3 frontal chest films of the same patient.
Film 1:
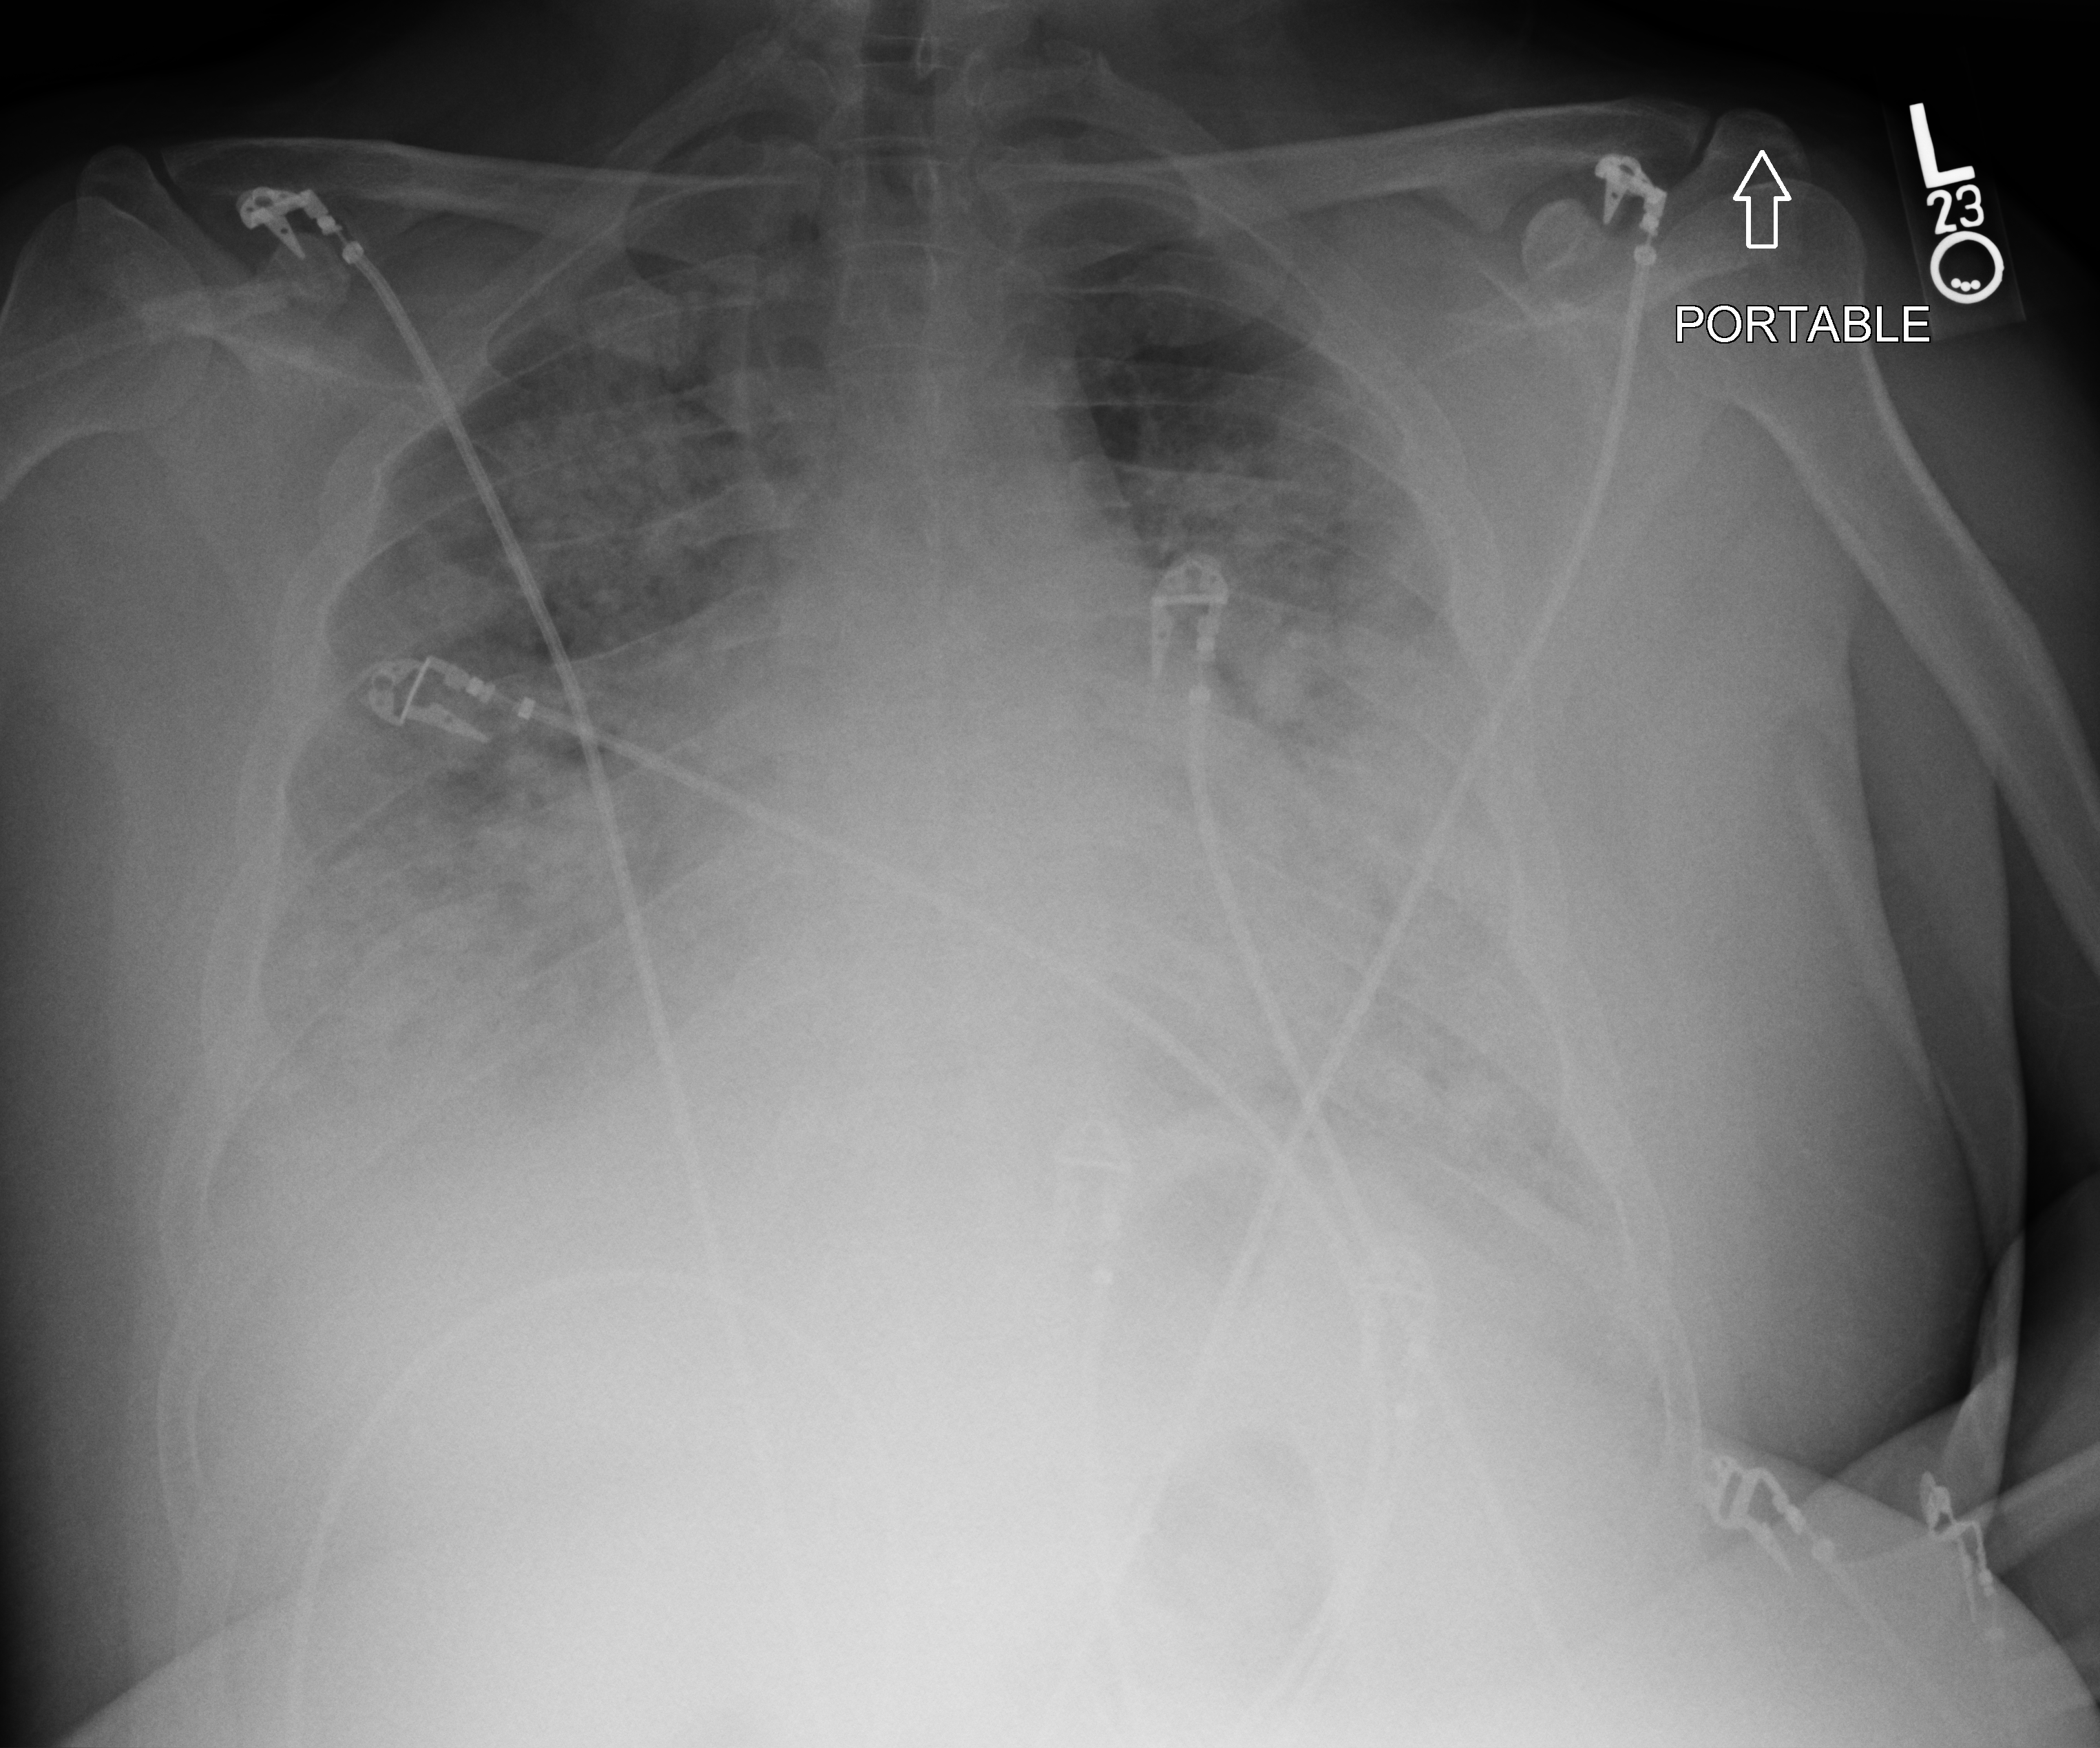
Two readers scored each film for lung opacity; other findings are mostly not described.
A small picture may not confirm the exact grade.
Right lung: the densest grade of opacity (grade 4, white-out), involving over 75%. Left lung: the densest grade of opacity (grade 4, white-out), involving 51–100% (readers differ).
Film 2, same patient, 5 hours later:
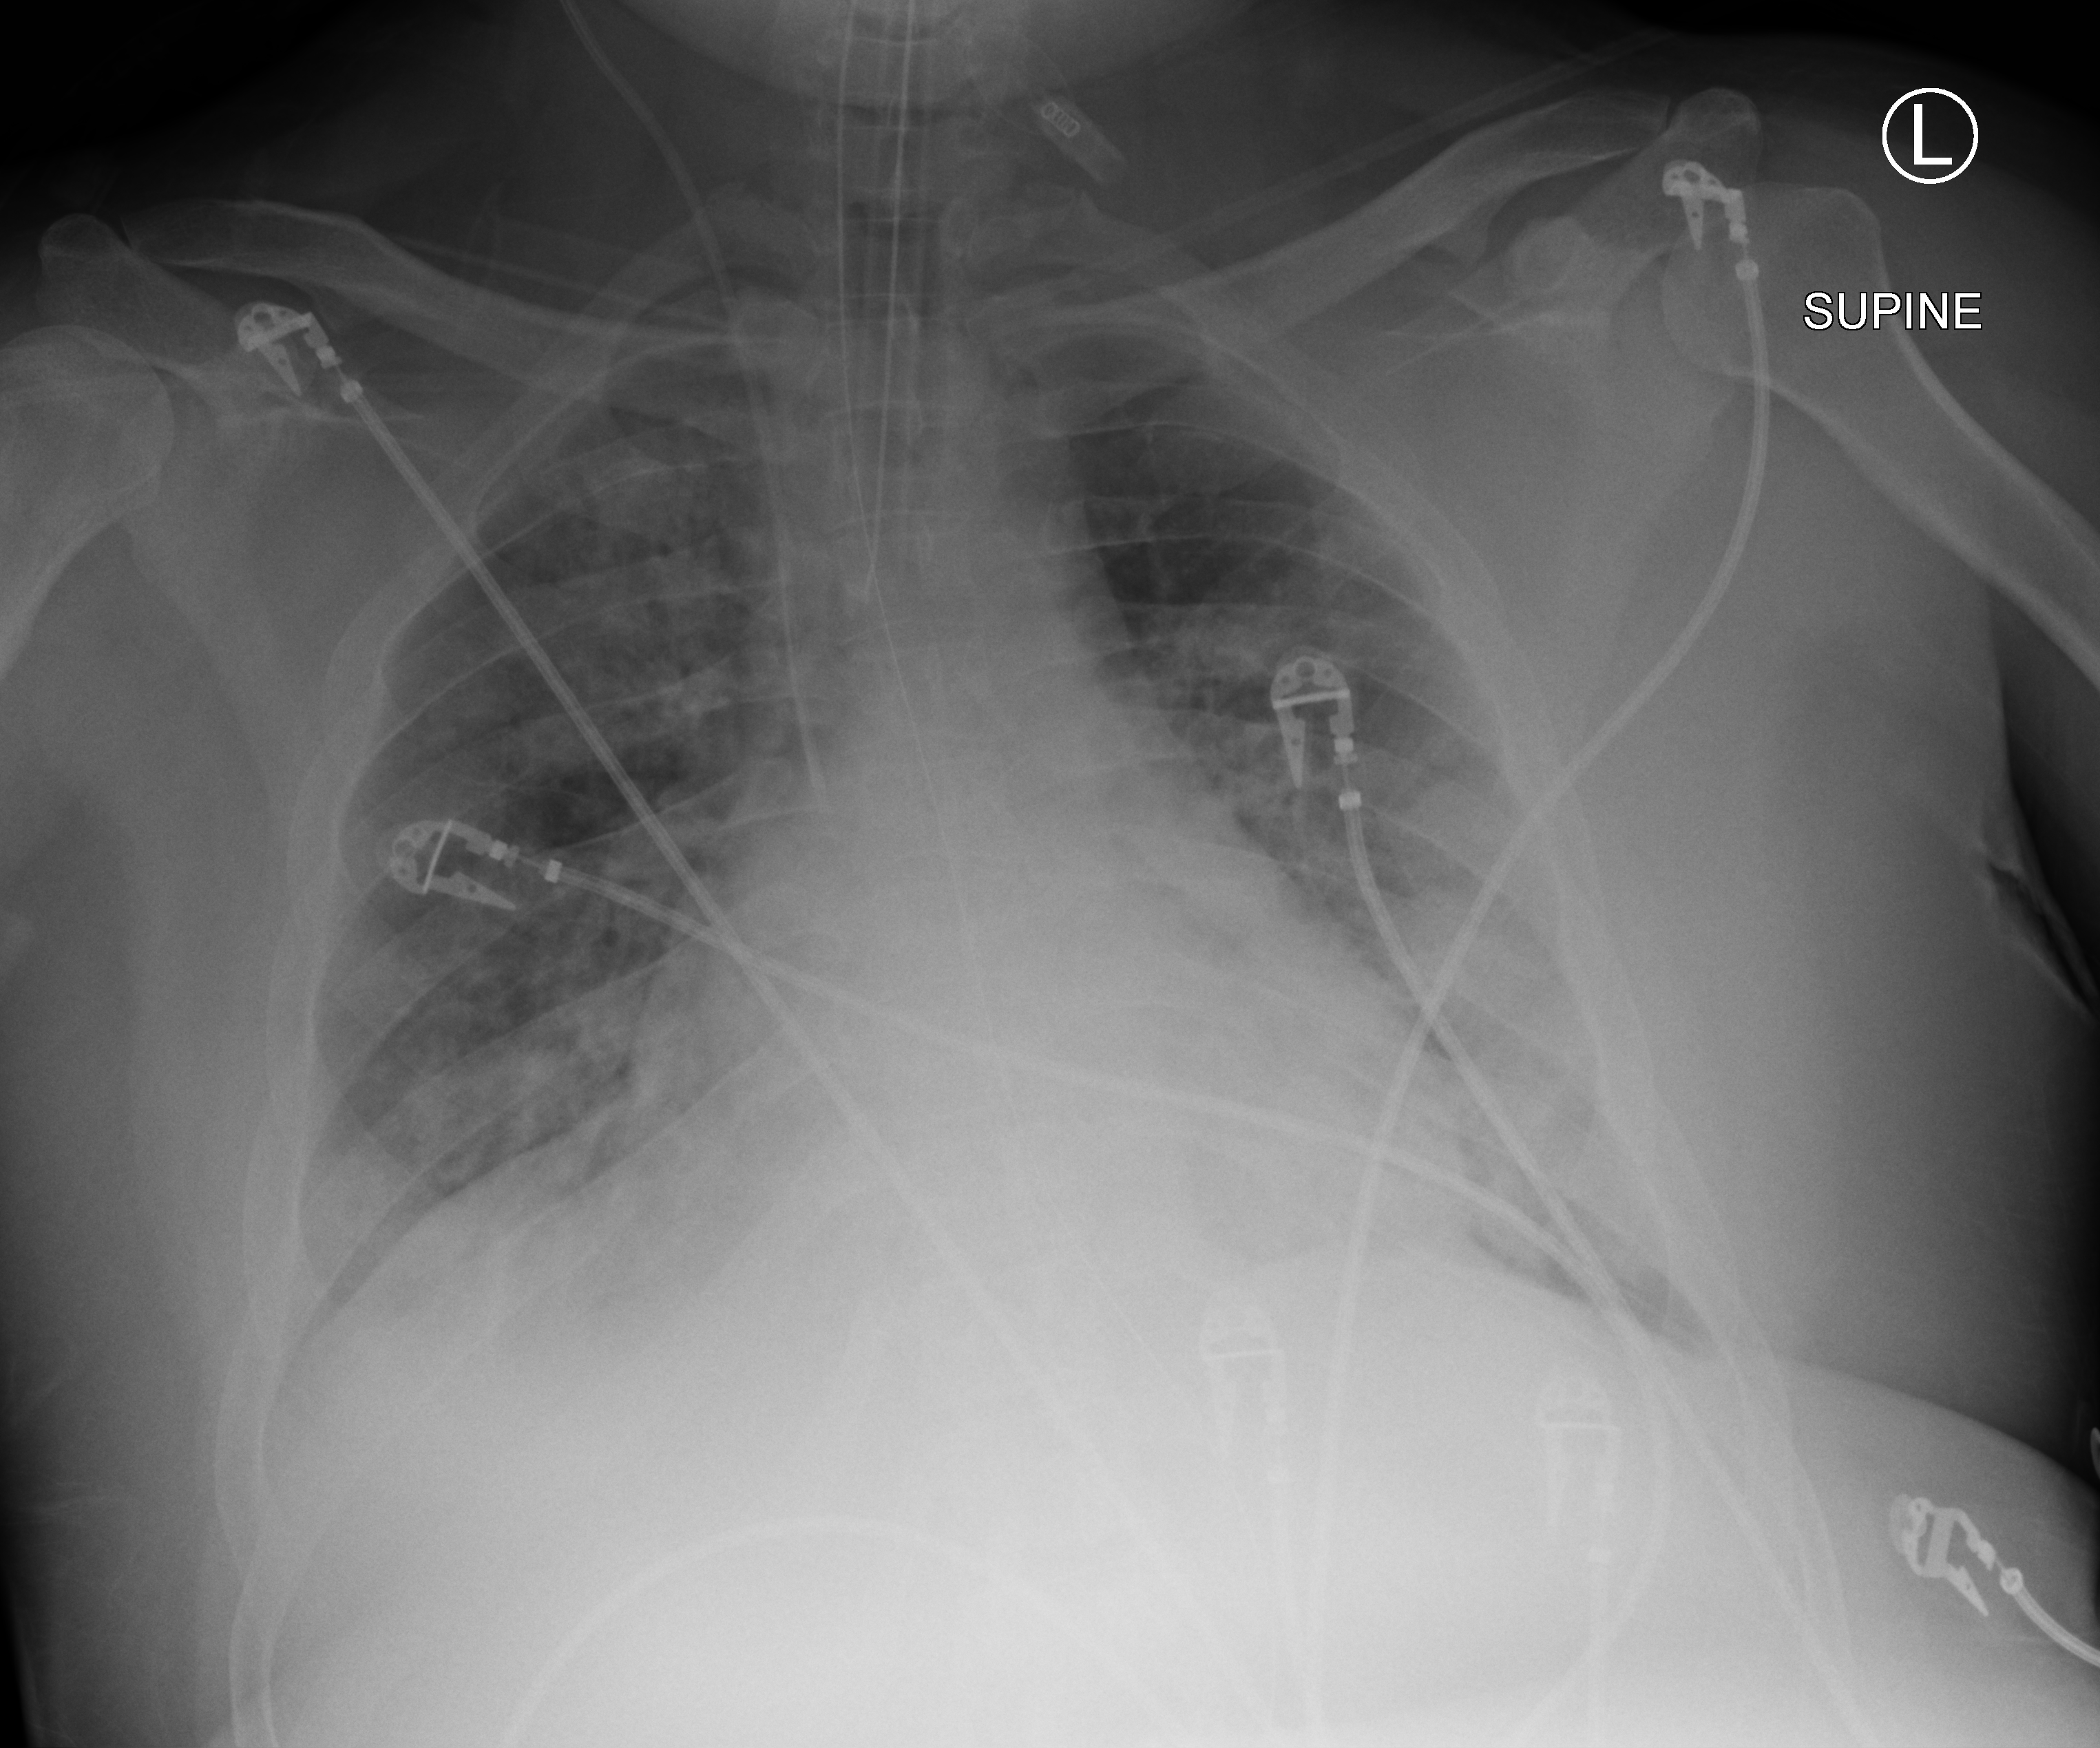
Right lung: mixed opacity, mostly consolidation, involving 51–100% (readers differ). Left lung: mixed opacity, mostly consolidation, involving 51–100% (readers differ).
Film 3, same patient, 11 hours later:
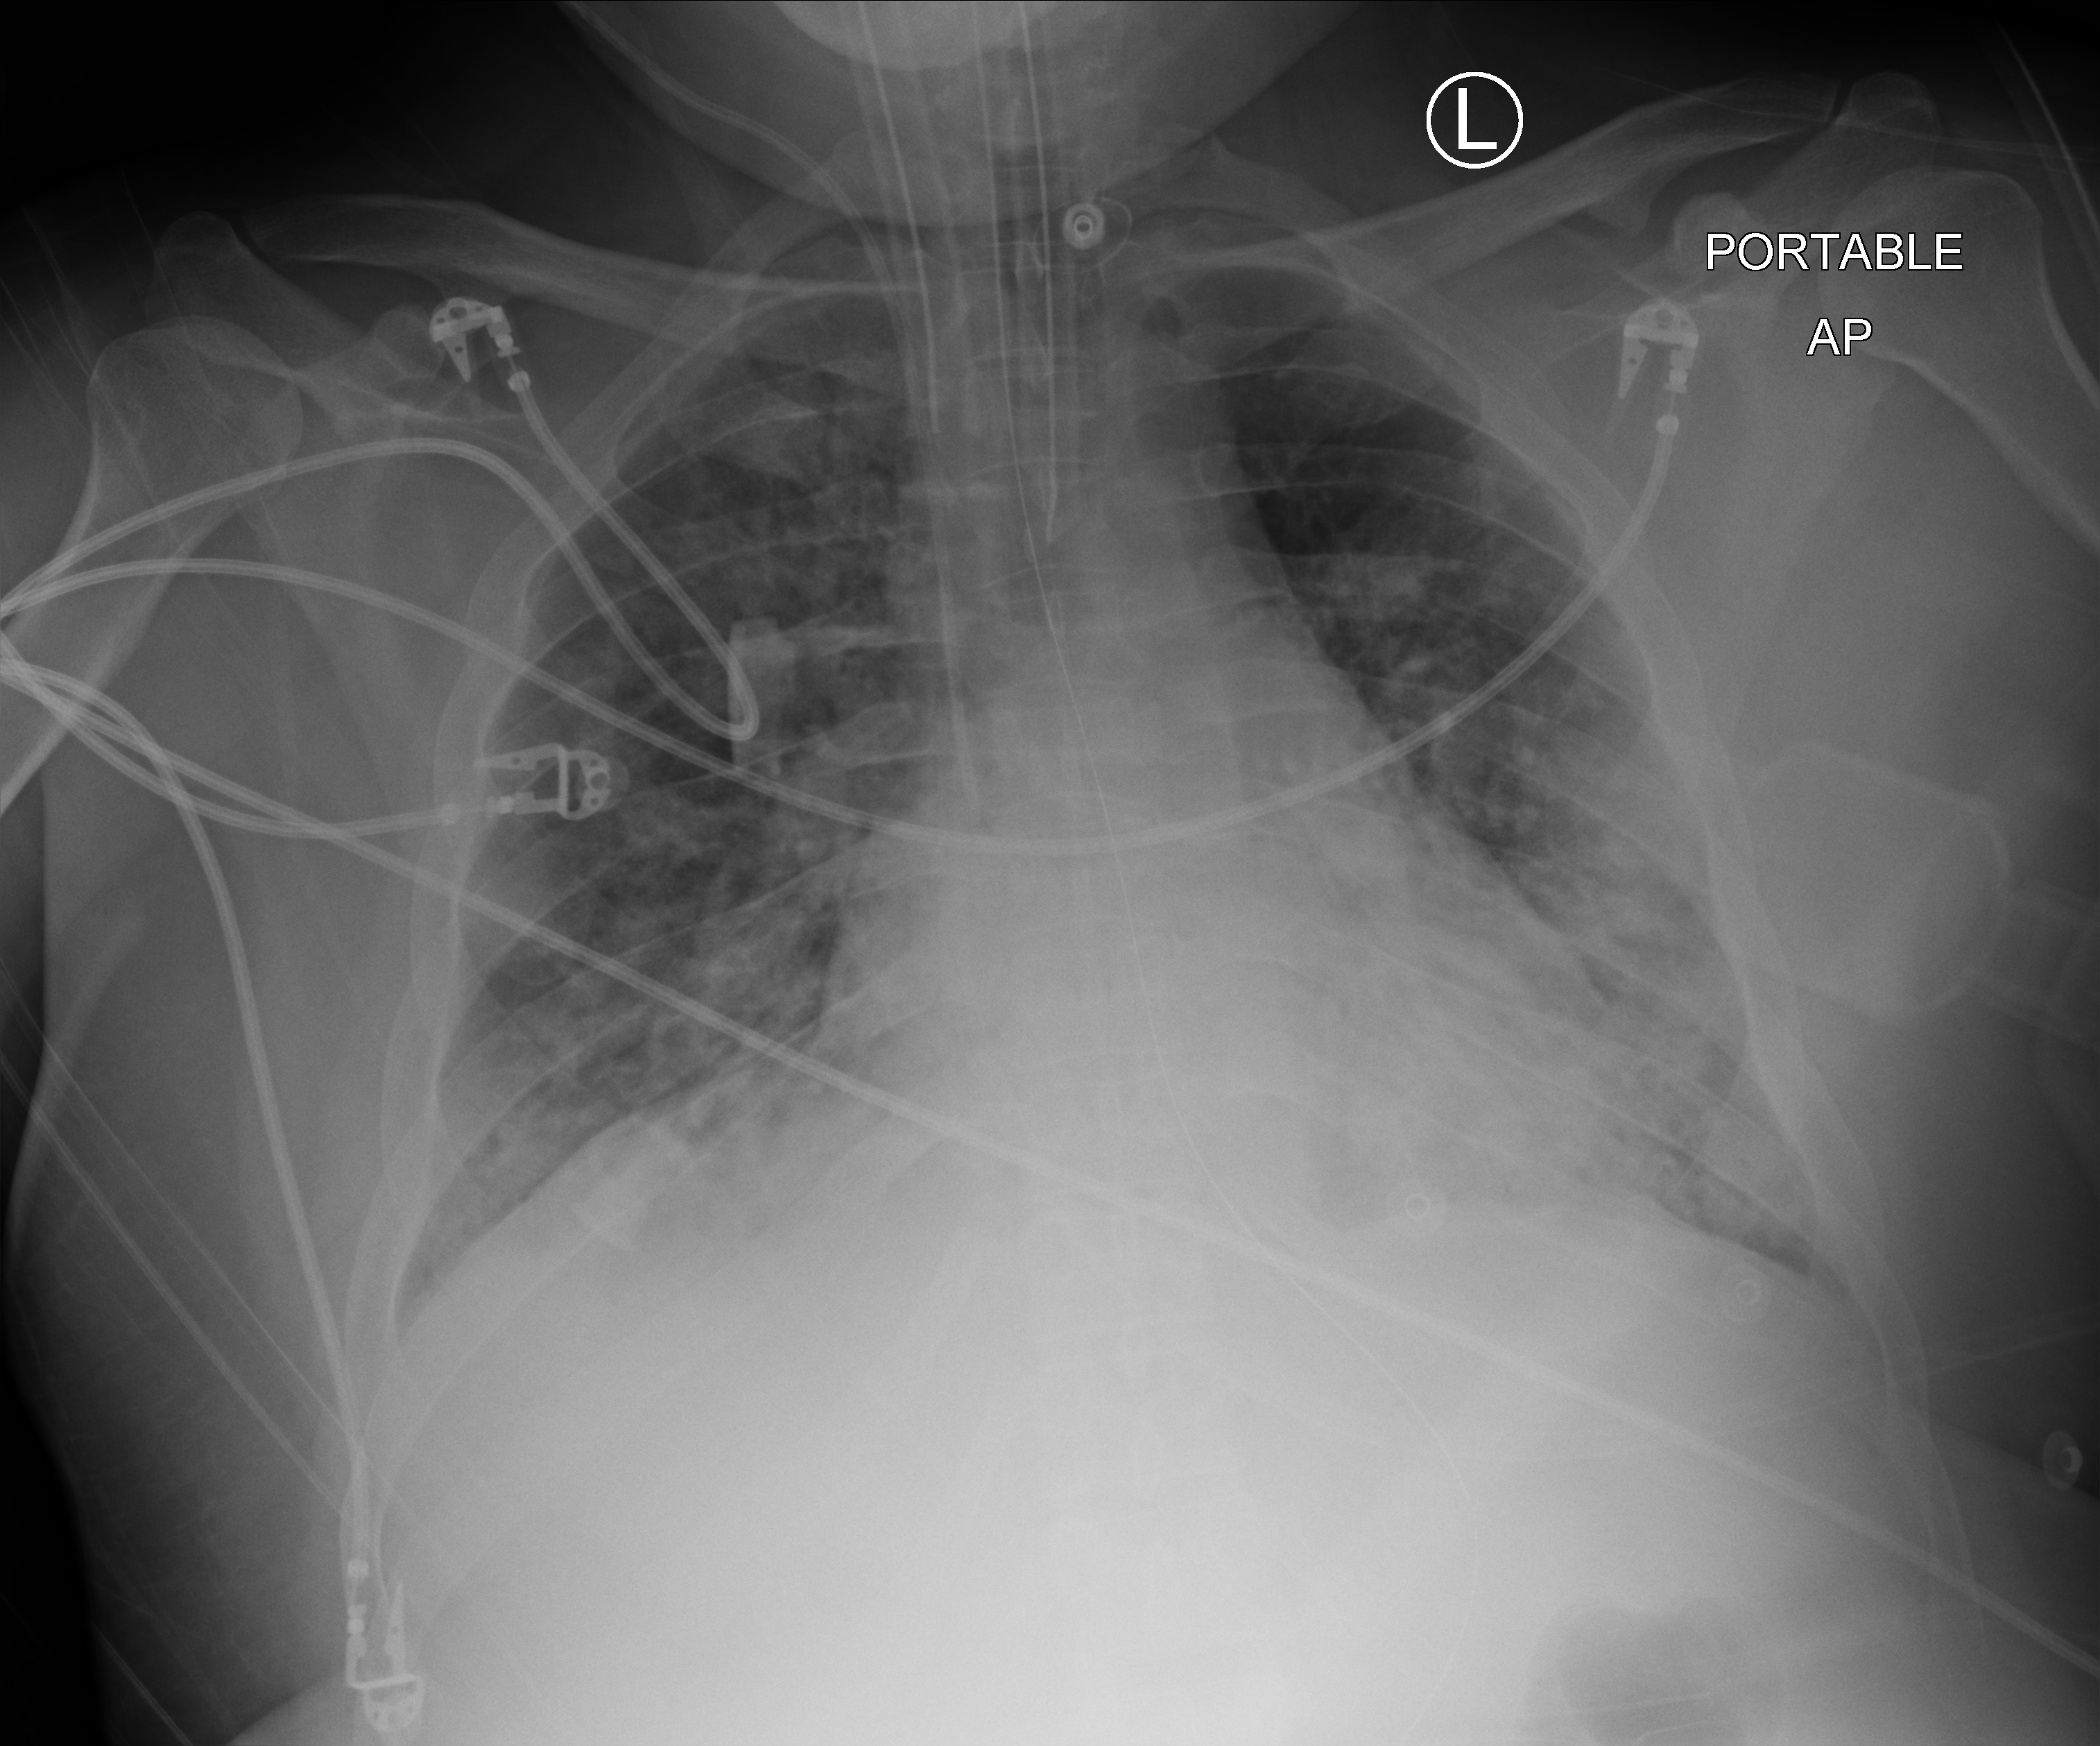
Right lung: one reader saw ground-glass opacity, involving 51–75%; the other saw mixed opacity, mostly ground-glass, involving over 75%. Left lung: mixed opacity, mostly ground-glass, involving 51–75%.
From the first film to the last, mean total extent fell from 7.5 to 6.5 of 8.